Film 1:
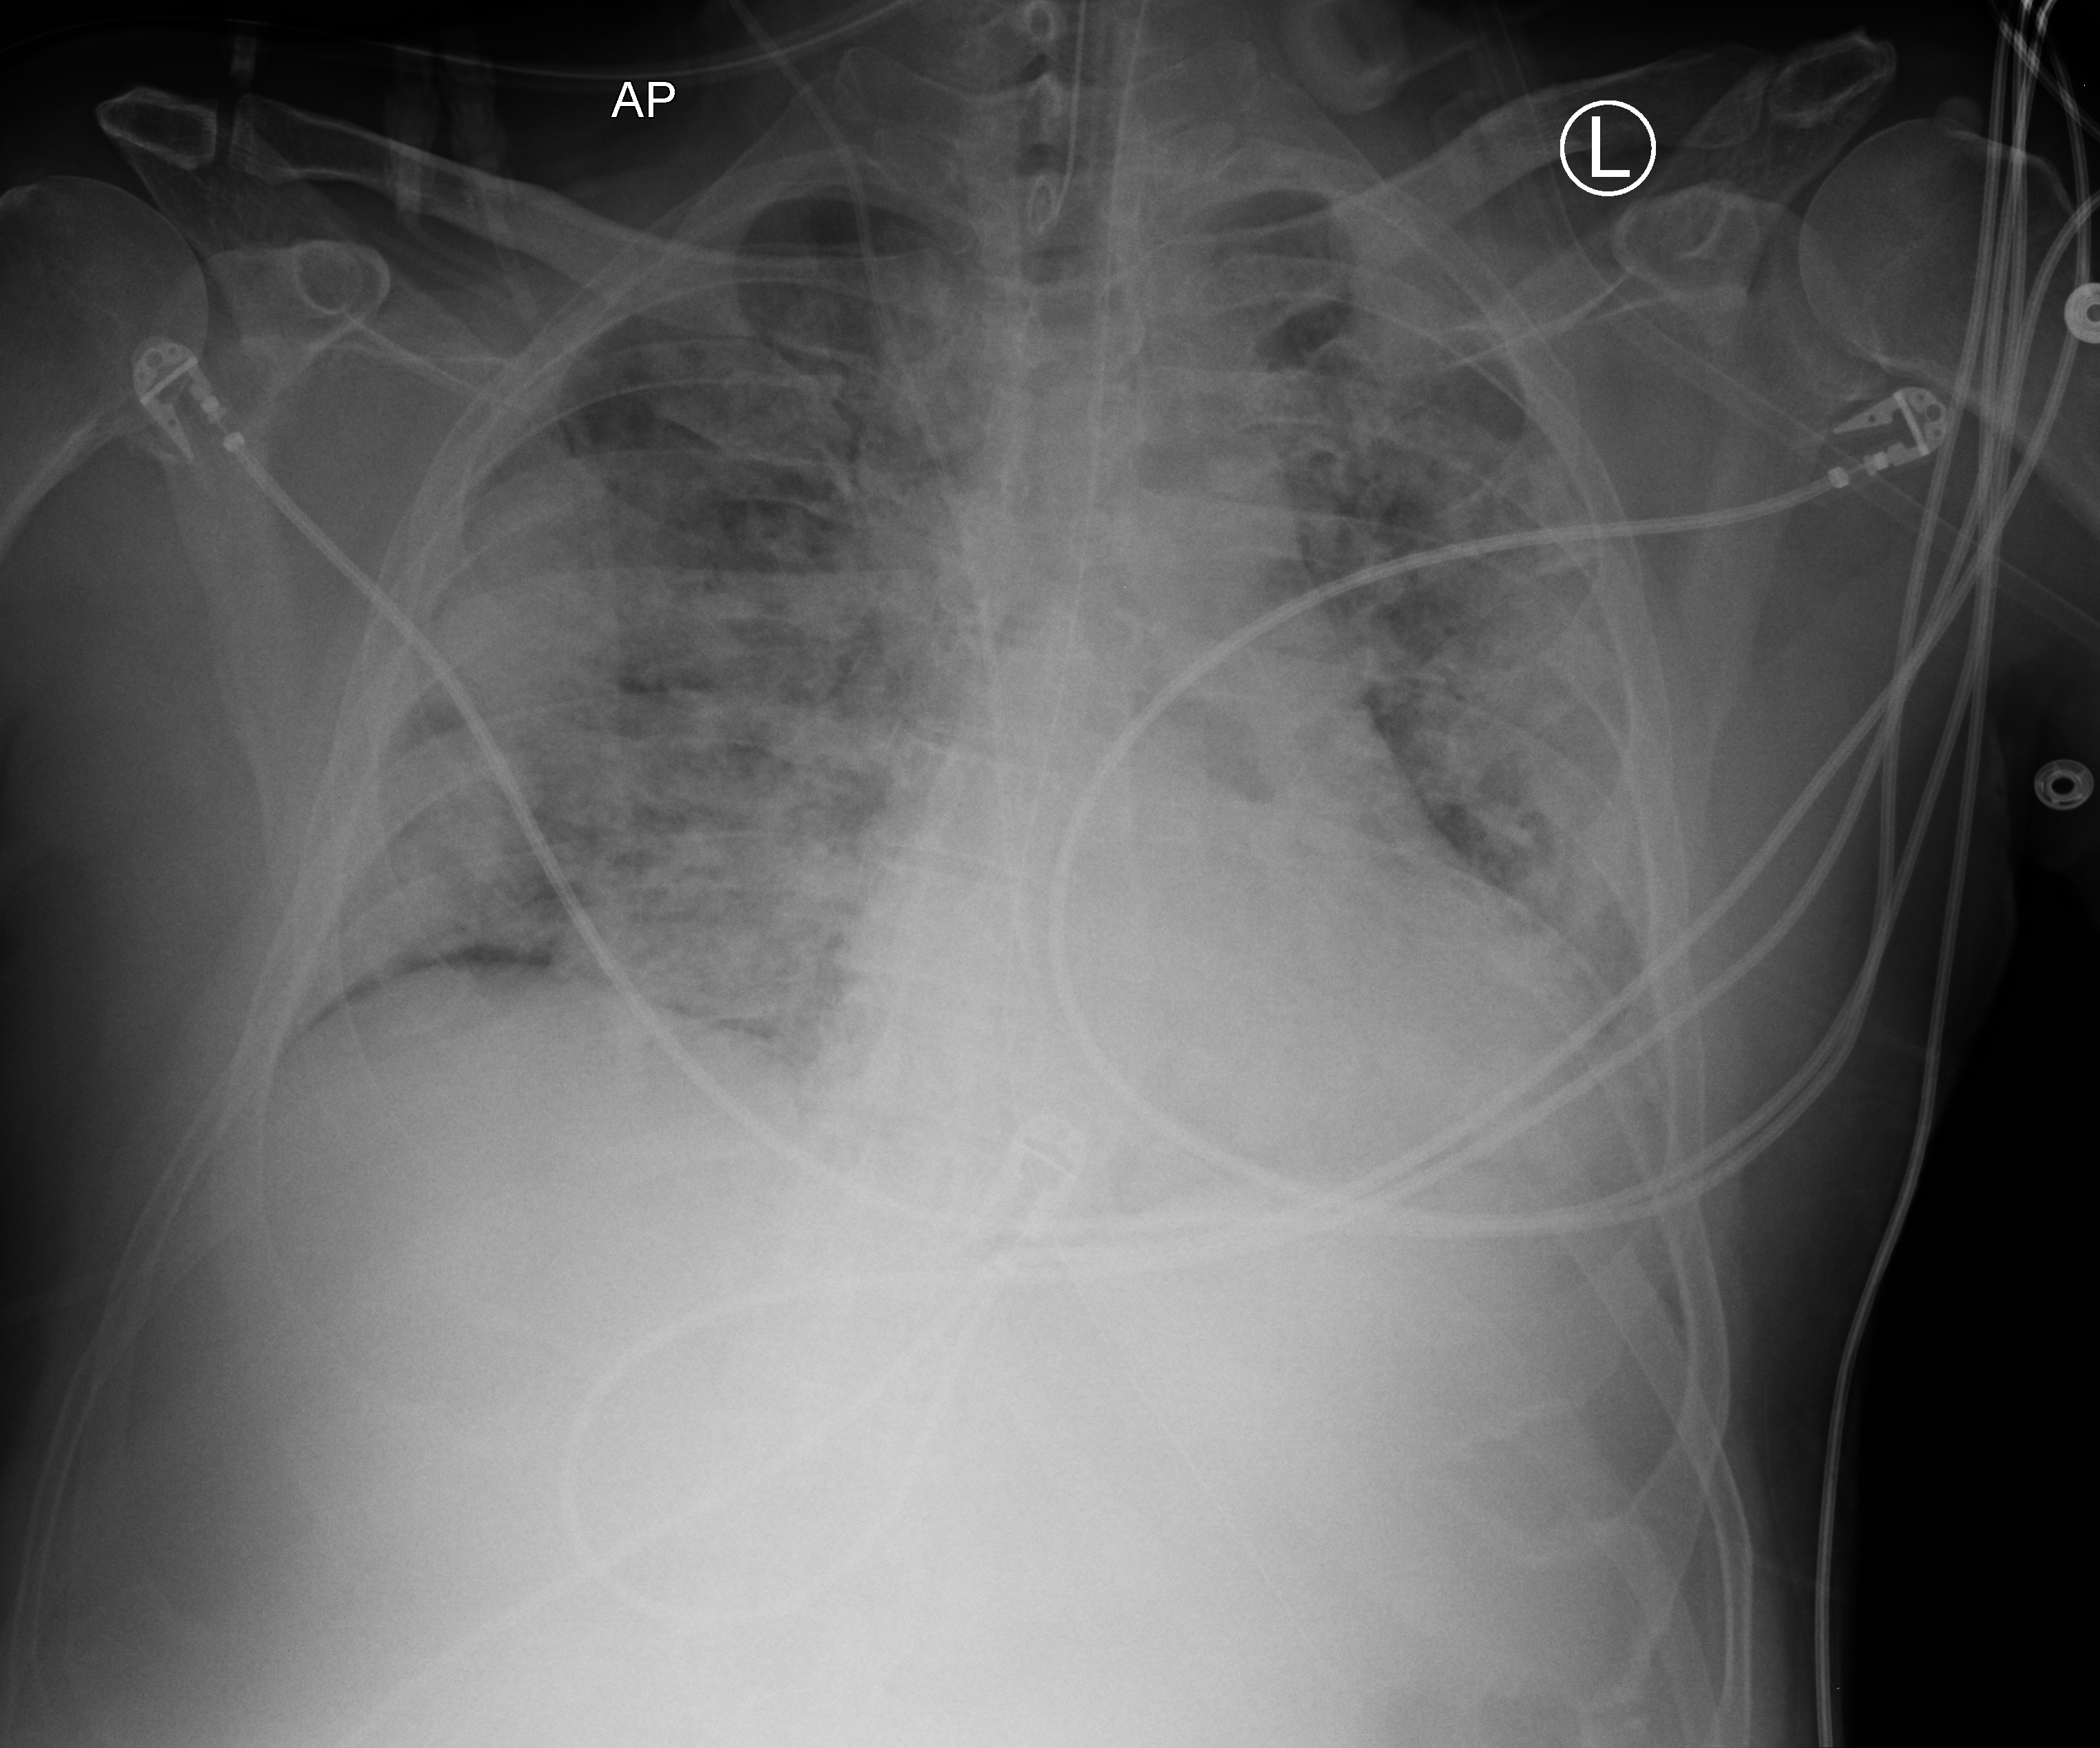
Frontal chest film.
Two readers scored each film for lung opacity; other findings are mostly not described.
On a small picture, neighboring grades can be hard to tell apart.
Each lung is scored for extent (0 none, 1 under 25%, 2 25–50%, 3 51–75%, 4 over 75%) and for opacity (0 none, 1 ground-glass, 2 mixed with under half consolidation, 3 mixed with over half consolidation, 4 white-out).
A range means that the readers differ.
Right lung extent 4, opacity 3; left lung extent 4, opacity 2–3. Mean totals: extent 8 of 8, opacity 5.5 of 8.
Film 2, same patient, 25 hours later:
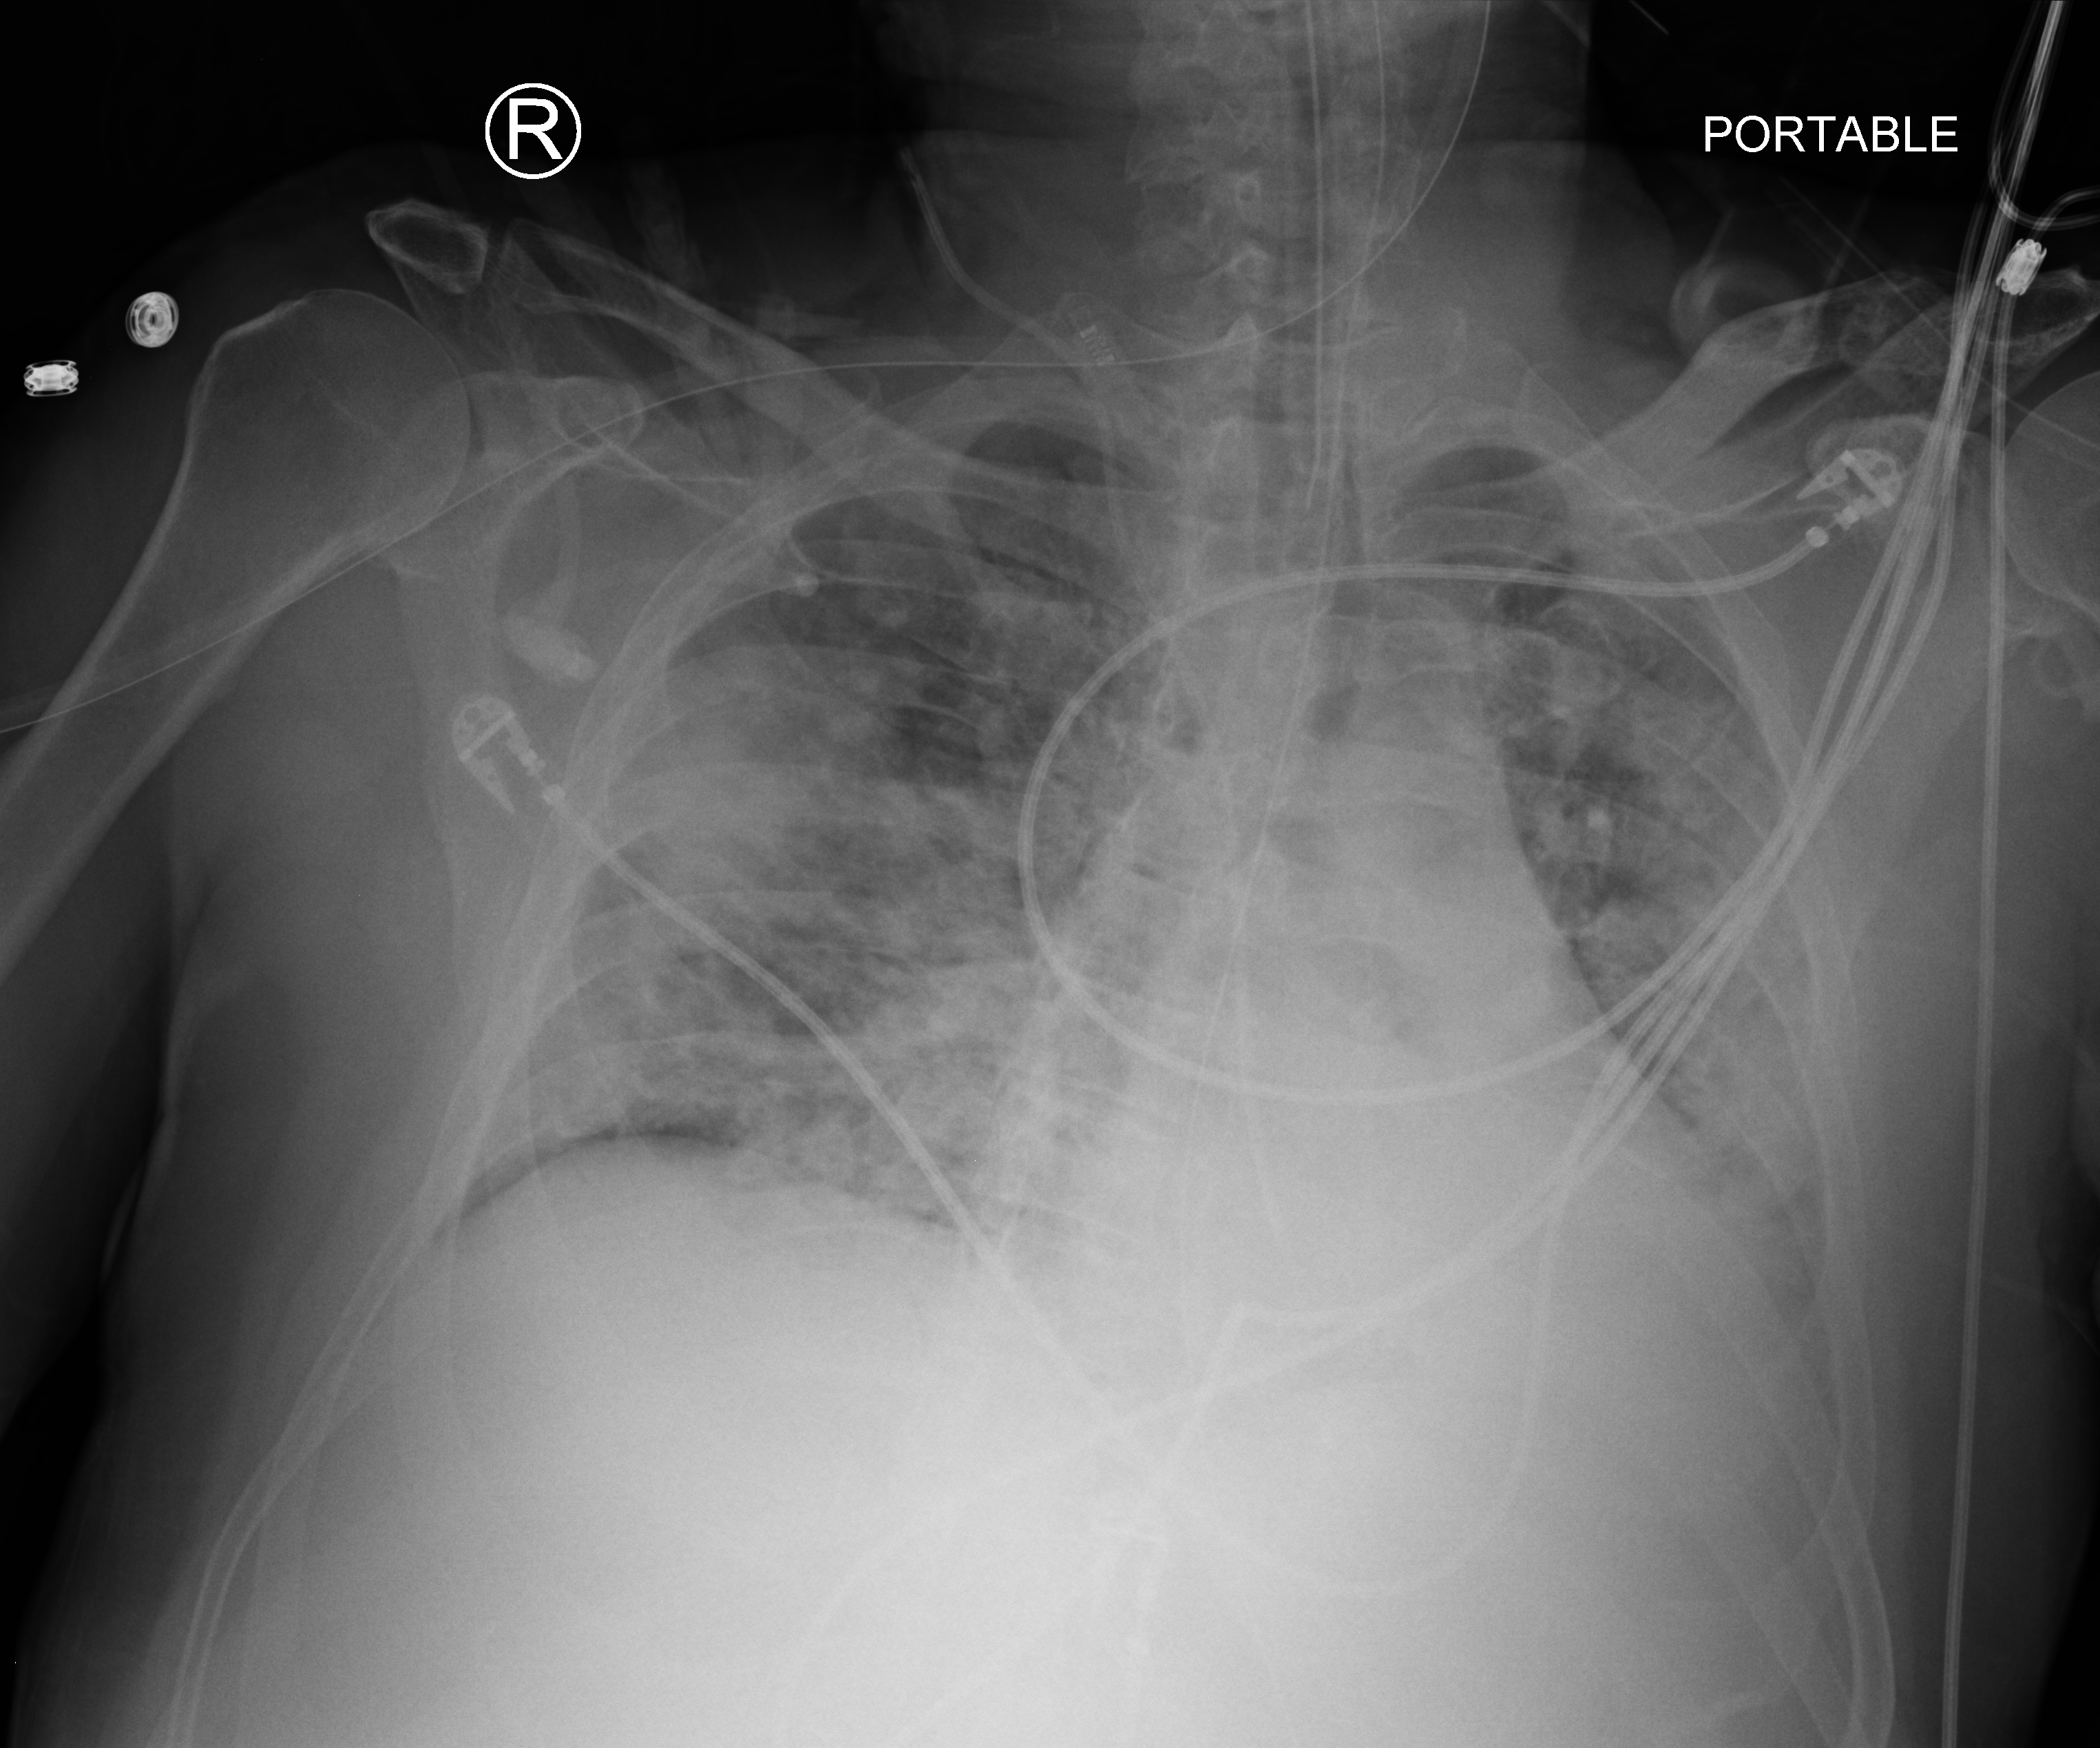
Right lung extent 4, opacity 2–3; left lung extent 4, opacity 2–3. Mean totals: extent 8 of 8, opacity 5 of 8.
Mean total extent is 8 of 8 on both the first and the last film.